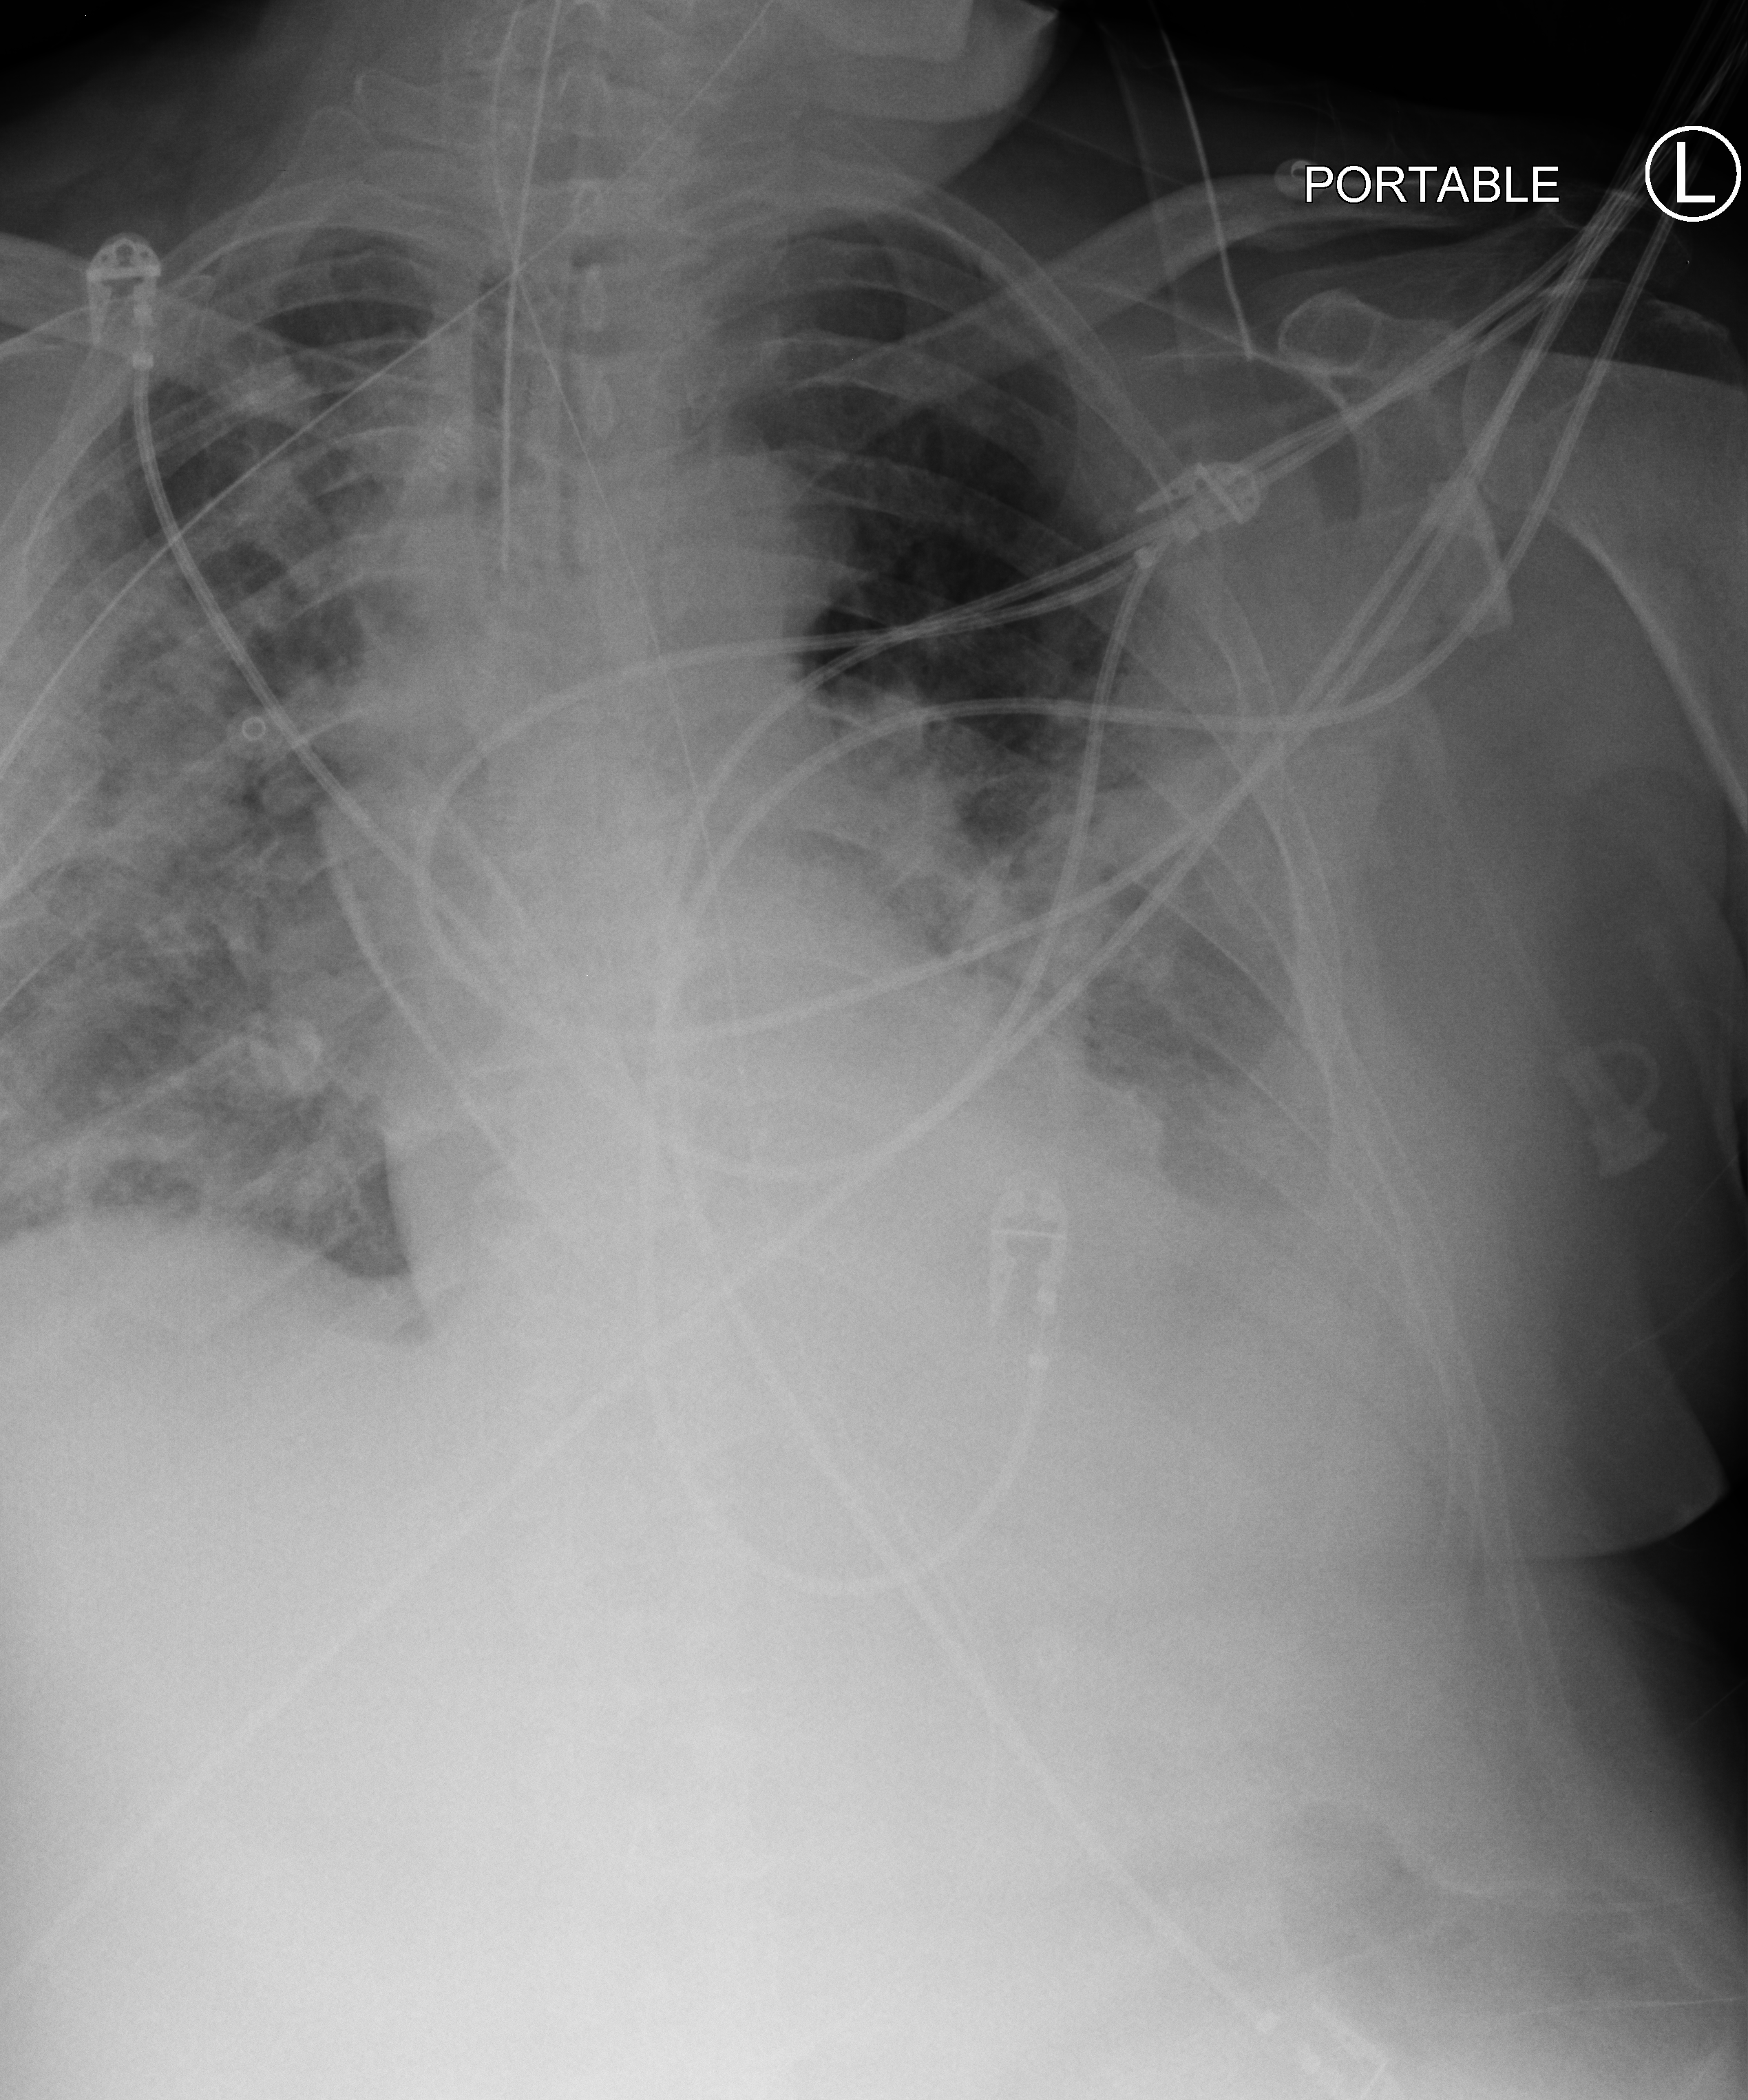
Chest X-ray, frontal view.
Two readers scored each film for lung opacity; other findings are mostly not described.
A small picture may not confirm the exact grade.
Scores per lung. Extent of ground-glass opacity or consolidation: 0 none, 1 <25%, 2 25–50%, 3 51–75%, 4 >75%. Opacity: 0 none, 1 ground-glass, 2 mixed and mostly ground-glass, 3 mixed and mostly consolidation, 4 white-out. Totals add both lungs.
Reader 1: extent right 4, left 3 (total 7); opacity right 3, left 3 (total 6).
Reader 2: extent right 3, left 2 (total 5); opacity right 3, left 3 (total 6).